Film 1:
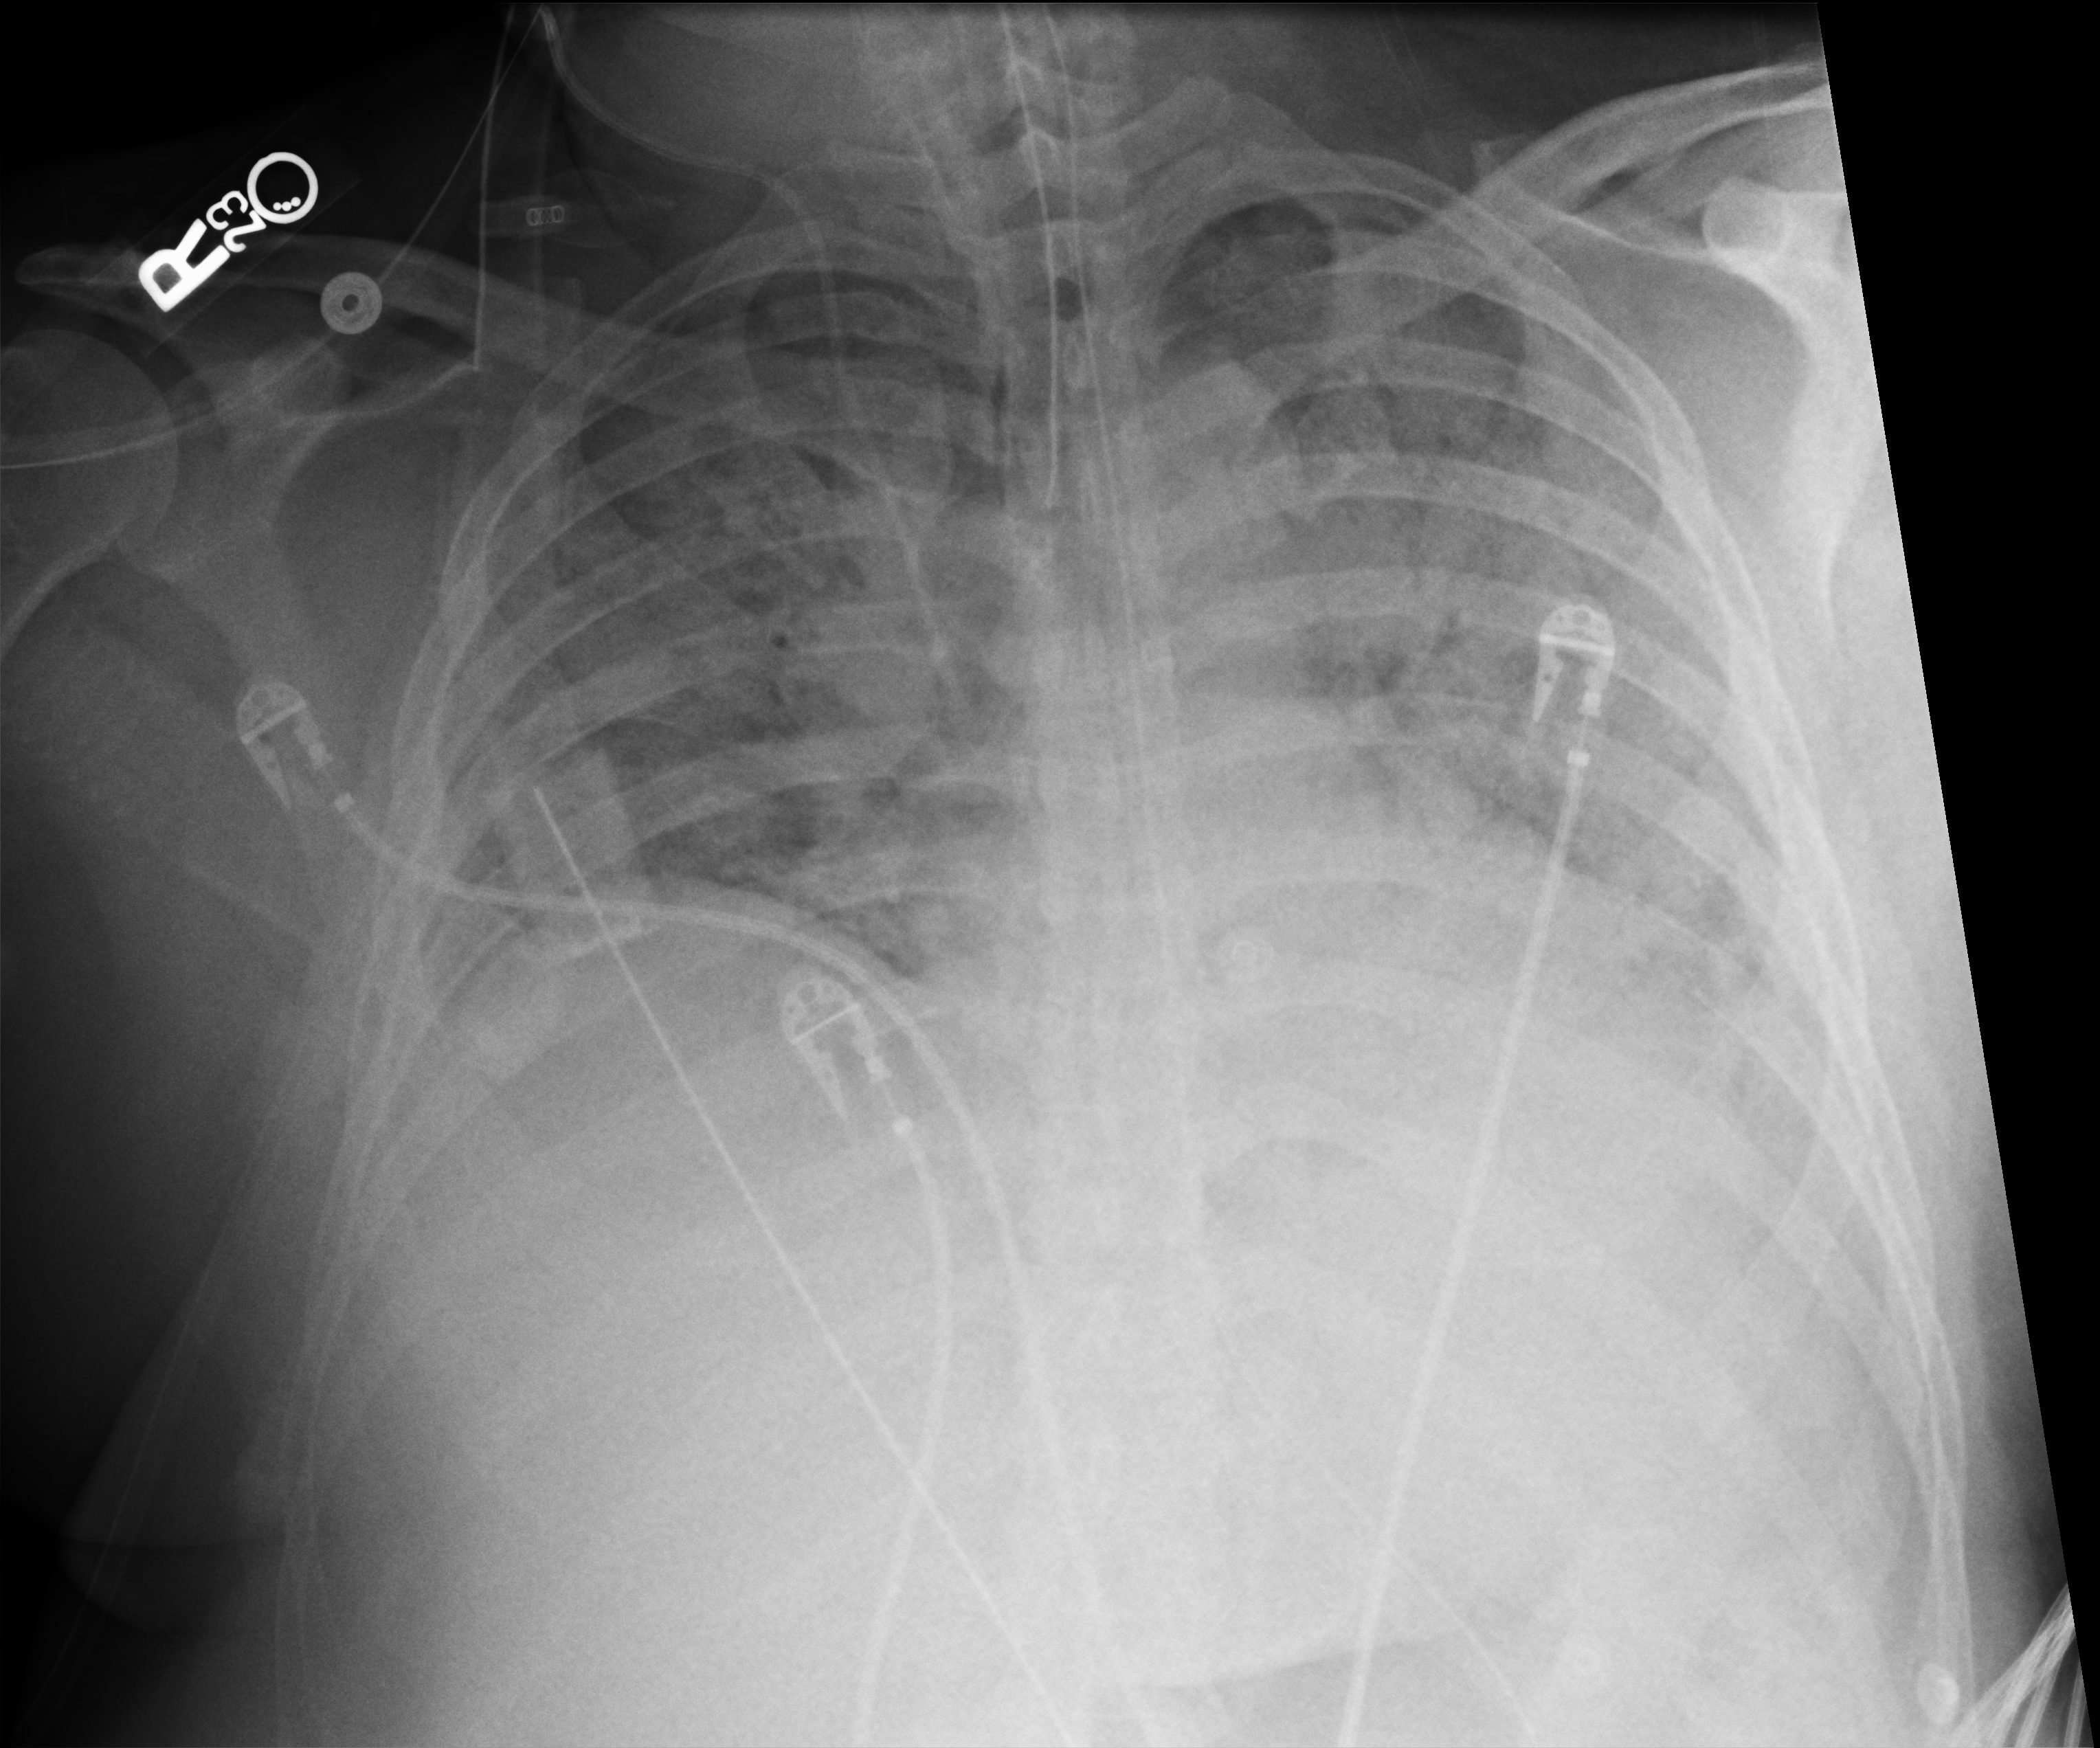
Chest X-ray, frontal view.
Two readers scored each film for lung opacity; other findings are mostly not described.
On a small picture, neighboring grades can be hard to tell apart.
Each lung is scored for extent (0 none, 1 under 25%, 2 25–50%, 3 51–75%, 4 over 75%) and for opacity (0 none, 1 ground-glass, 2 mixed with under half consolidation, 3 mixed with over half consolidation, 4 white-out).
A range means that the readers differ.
Right lung extent 4, opacity 3–4; left lung extent 4, opacity 3–4. Mean totals: extent 8 of 8, opacity 7 of 8.
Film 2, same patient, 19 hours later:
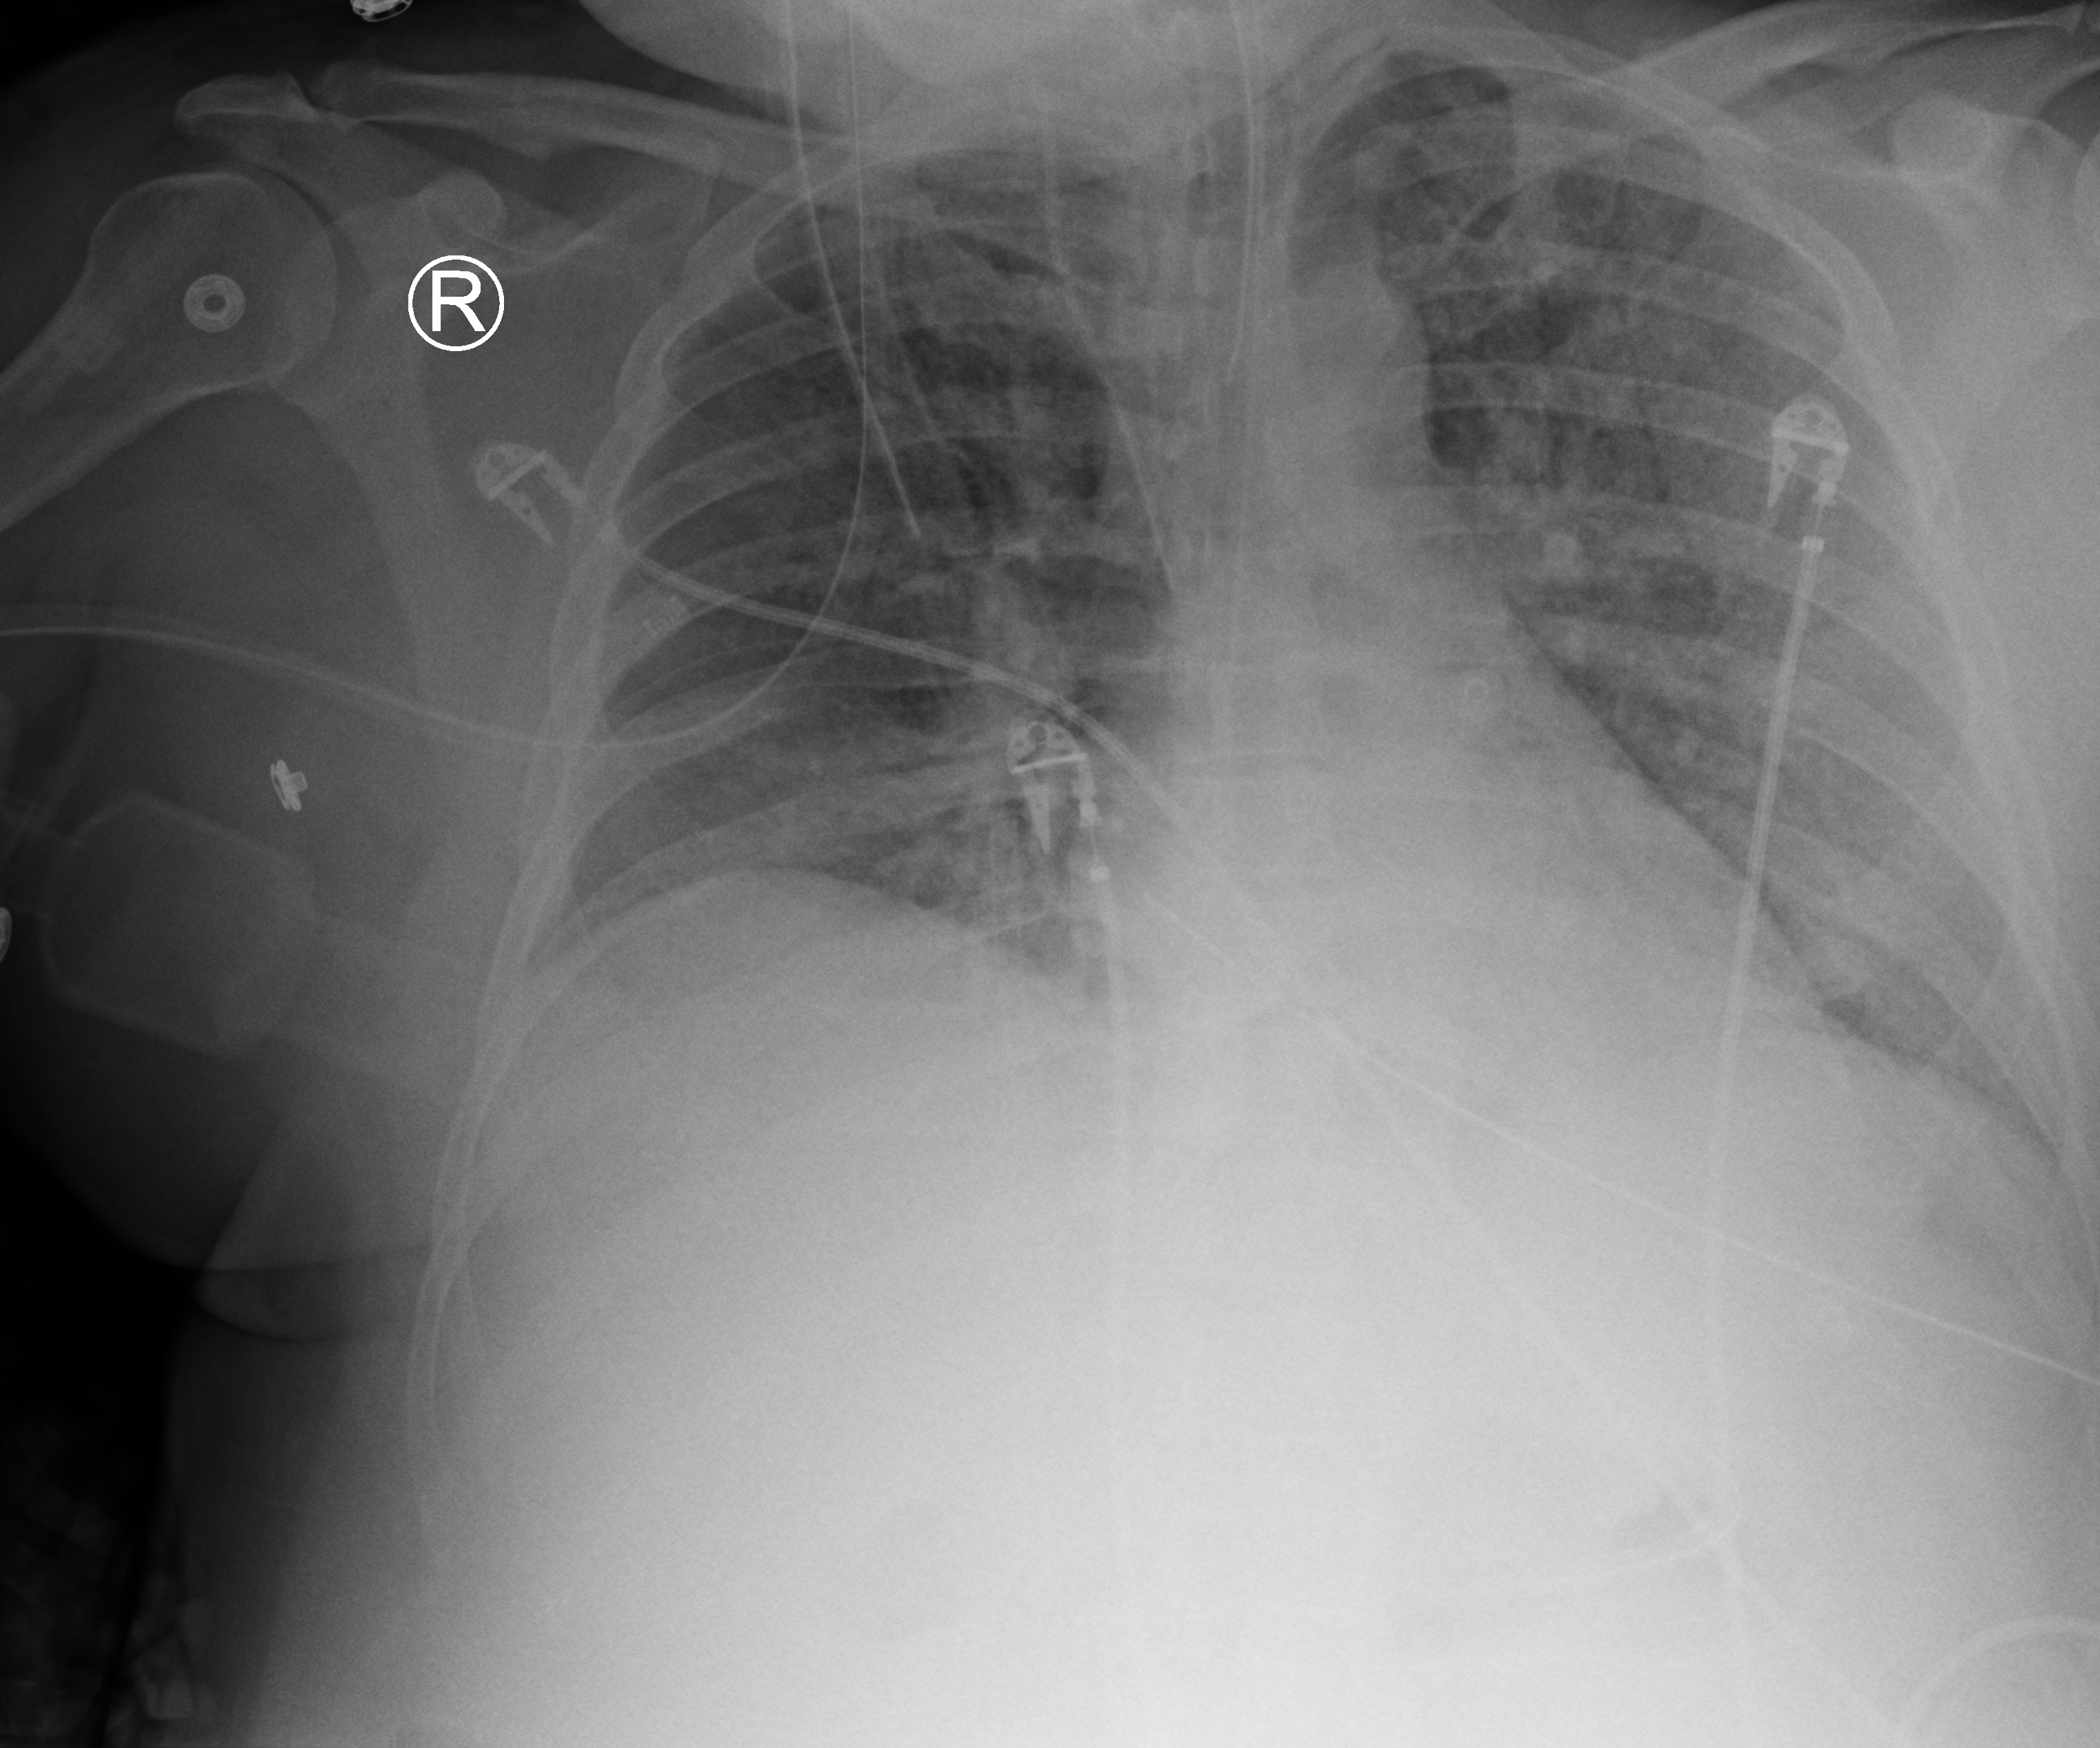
Right lung extent 3, opacity 2; left lung extent 4, opacity 2. Mean totals: extent 7 of 8, opacity 4 of 8.
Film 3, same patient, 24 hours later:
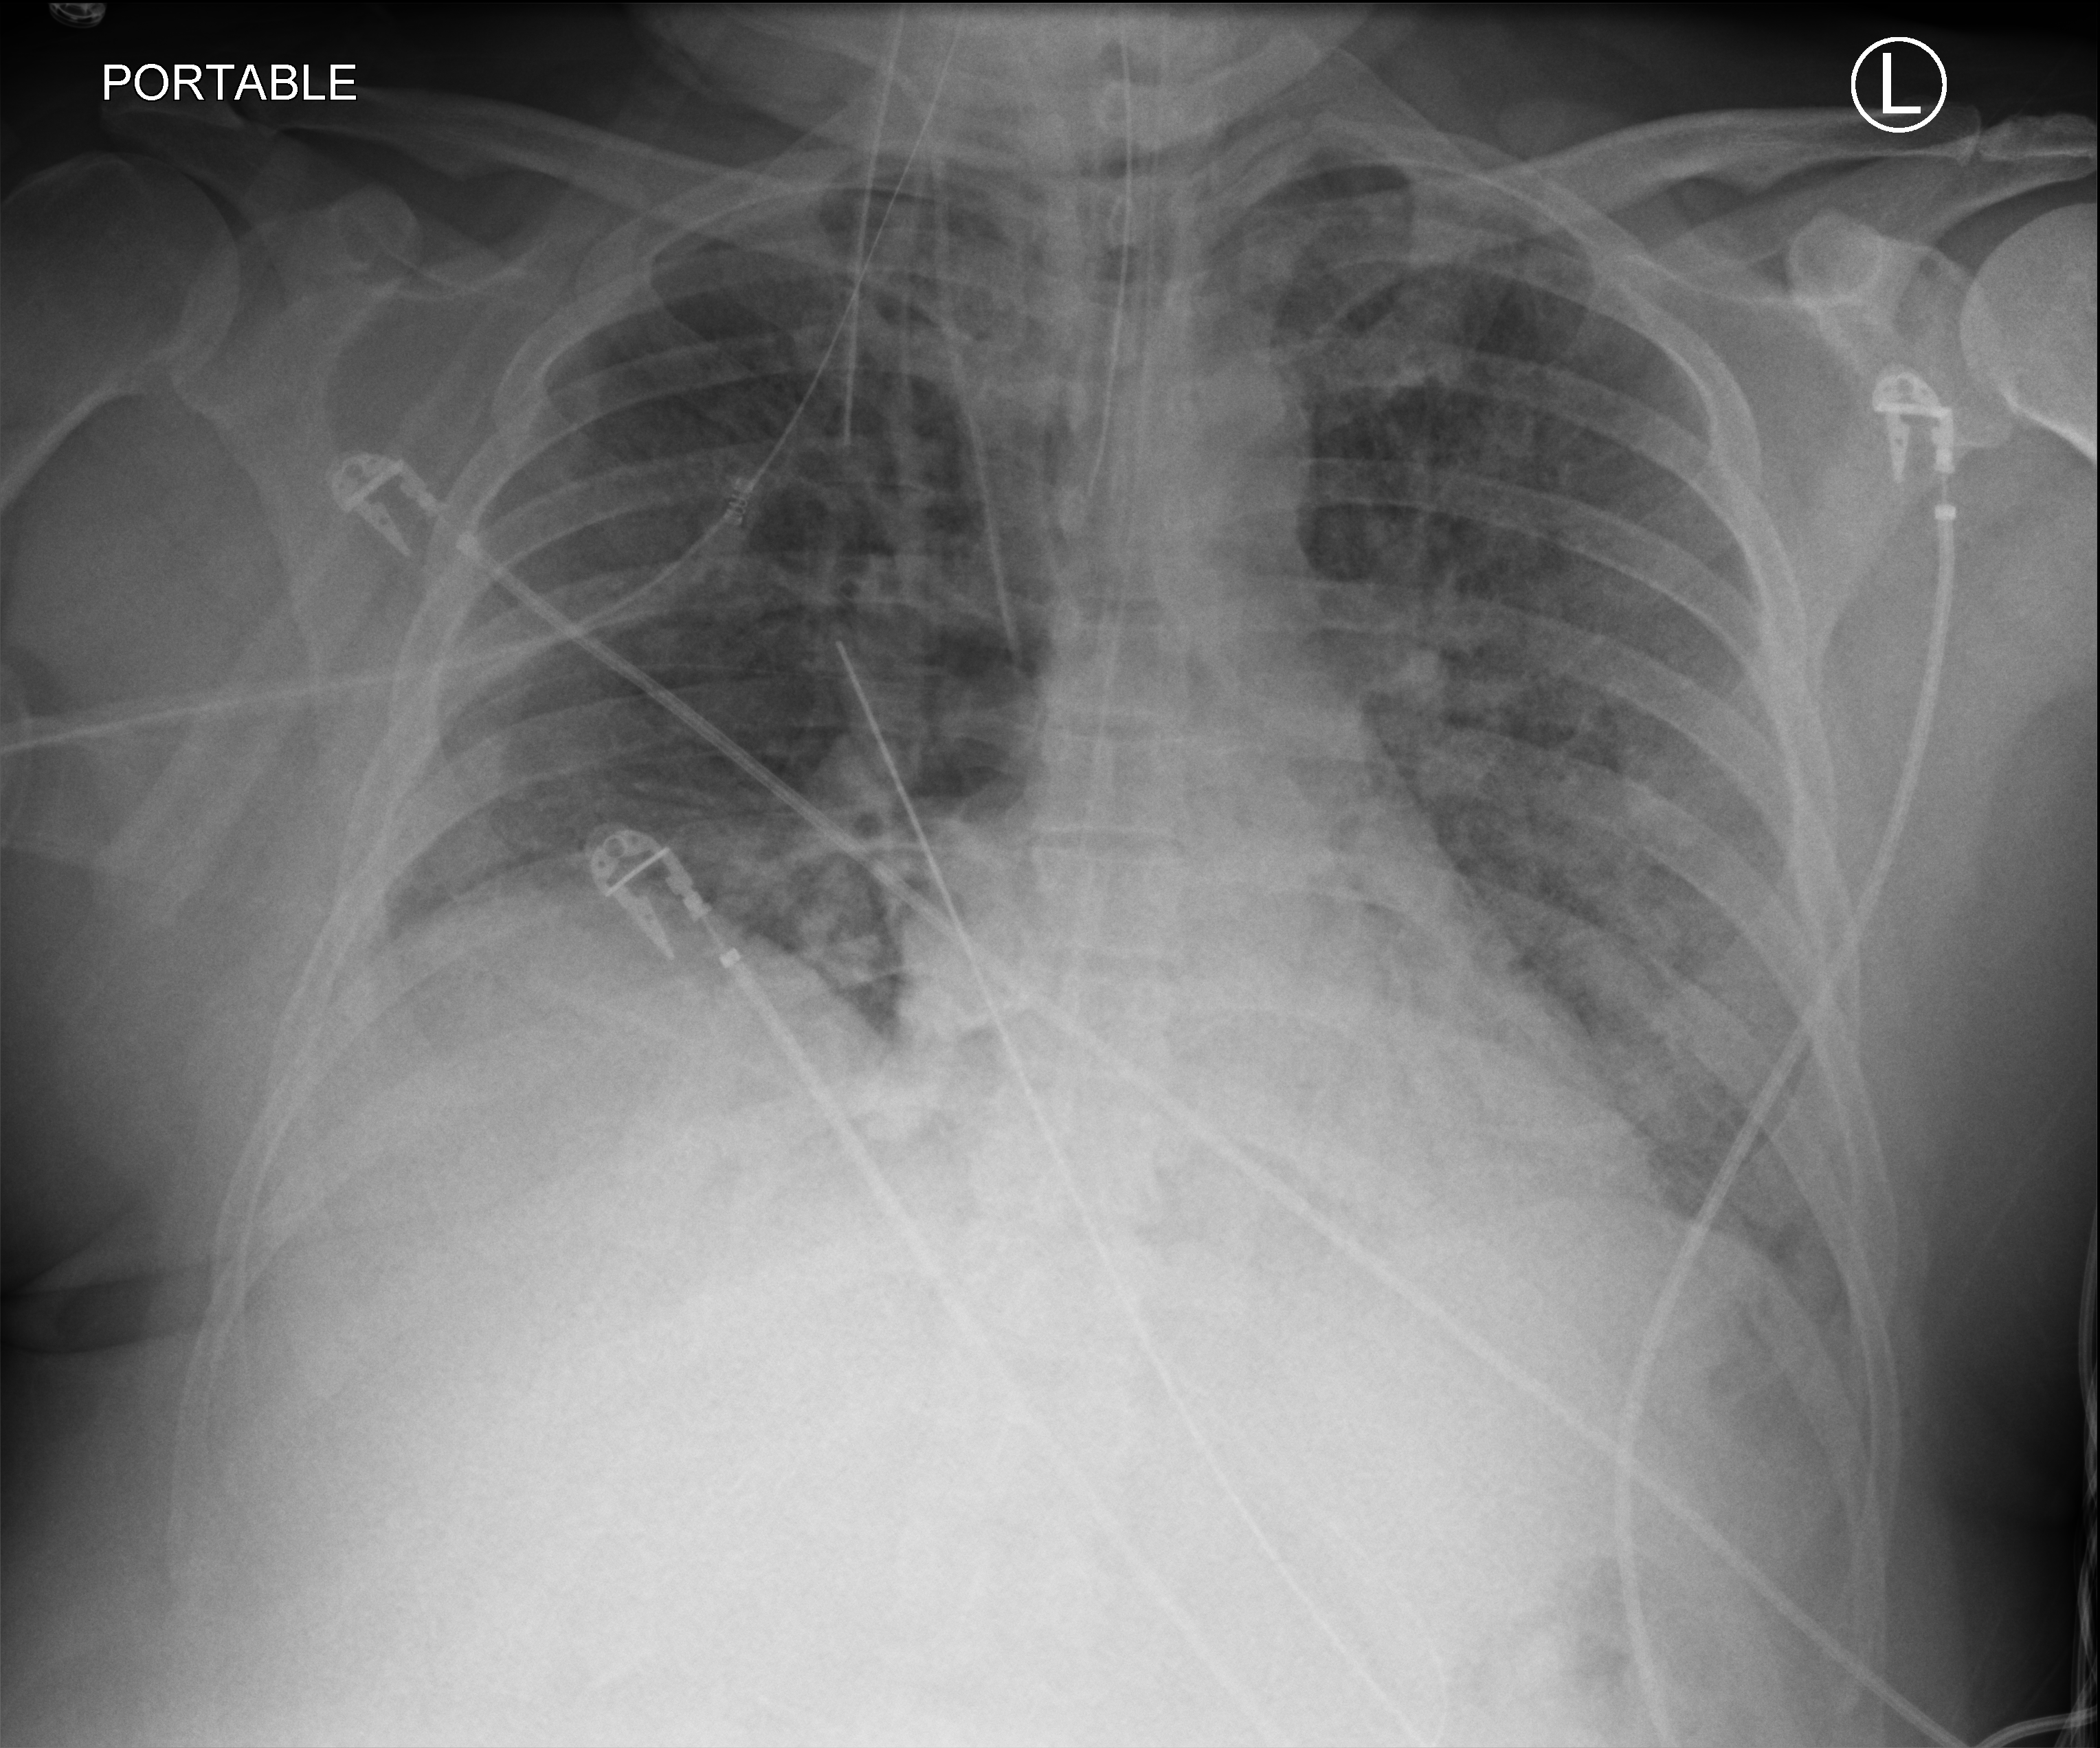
Right lung extent 1–3, opacity 2–3; left lung extent 4, opacity 2. Mean totals: extent 6 of 8, opacity 4.5 of 8.
Mean total extent fell from 8 of 8 on the first film to 6 on the last.